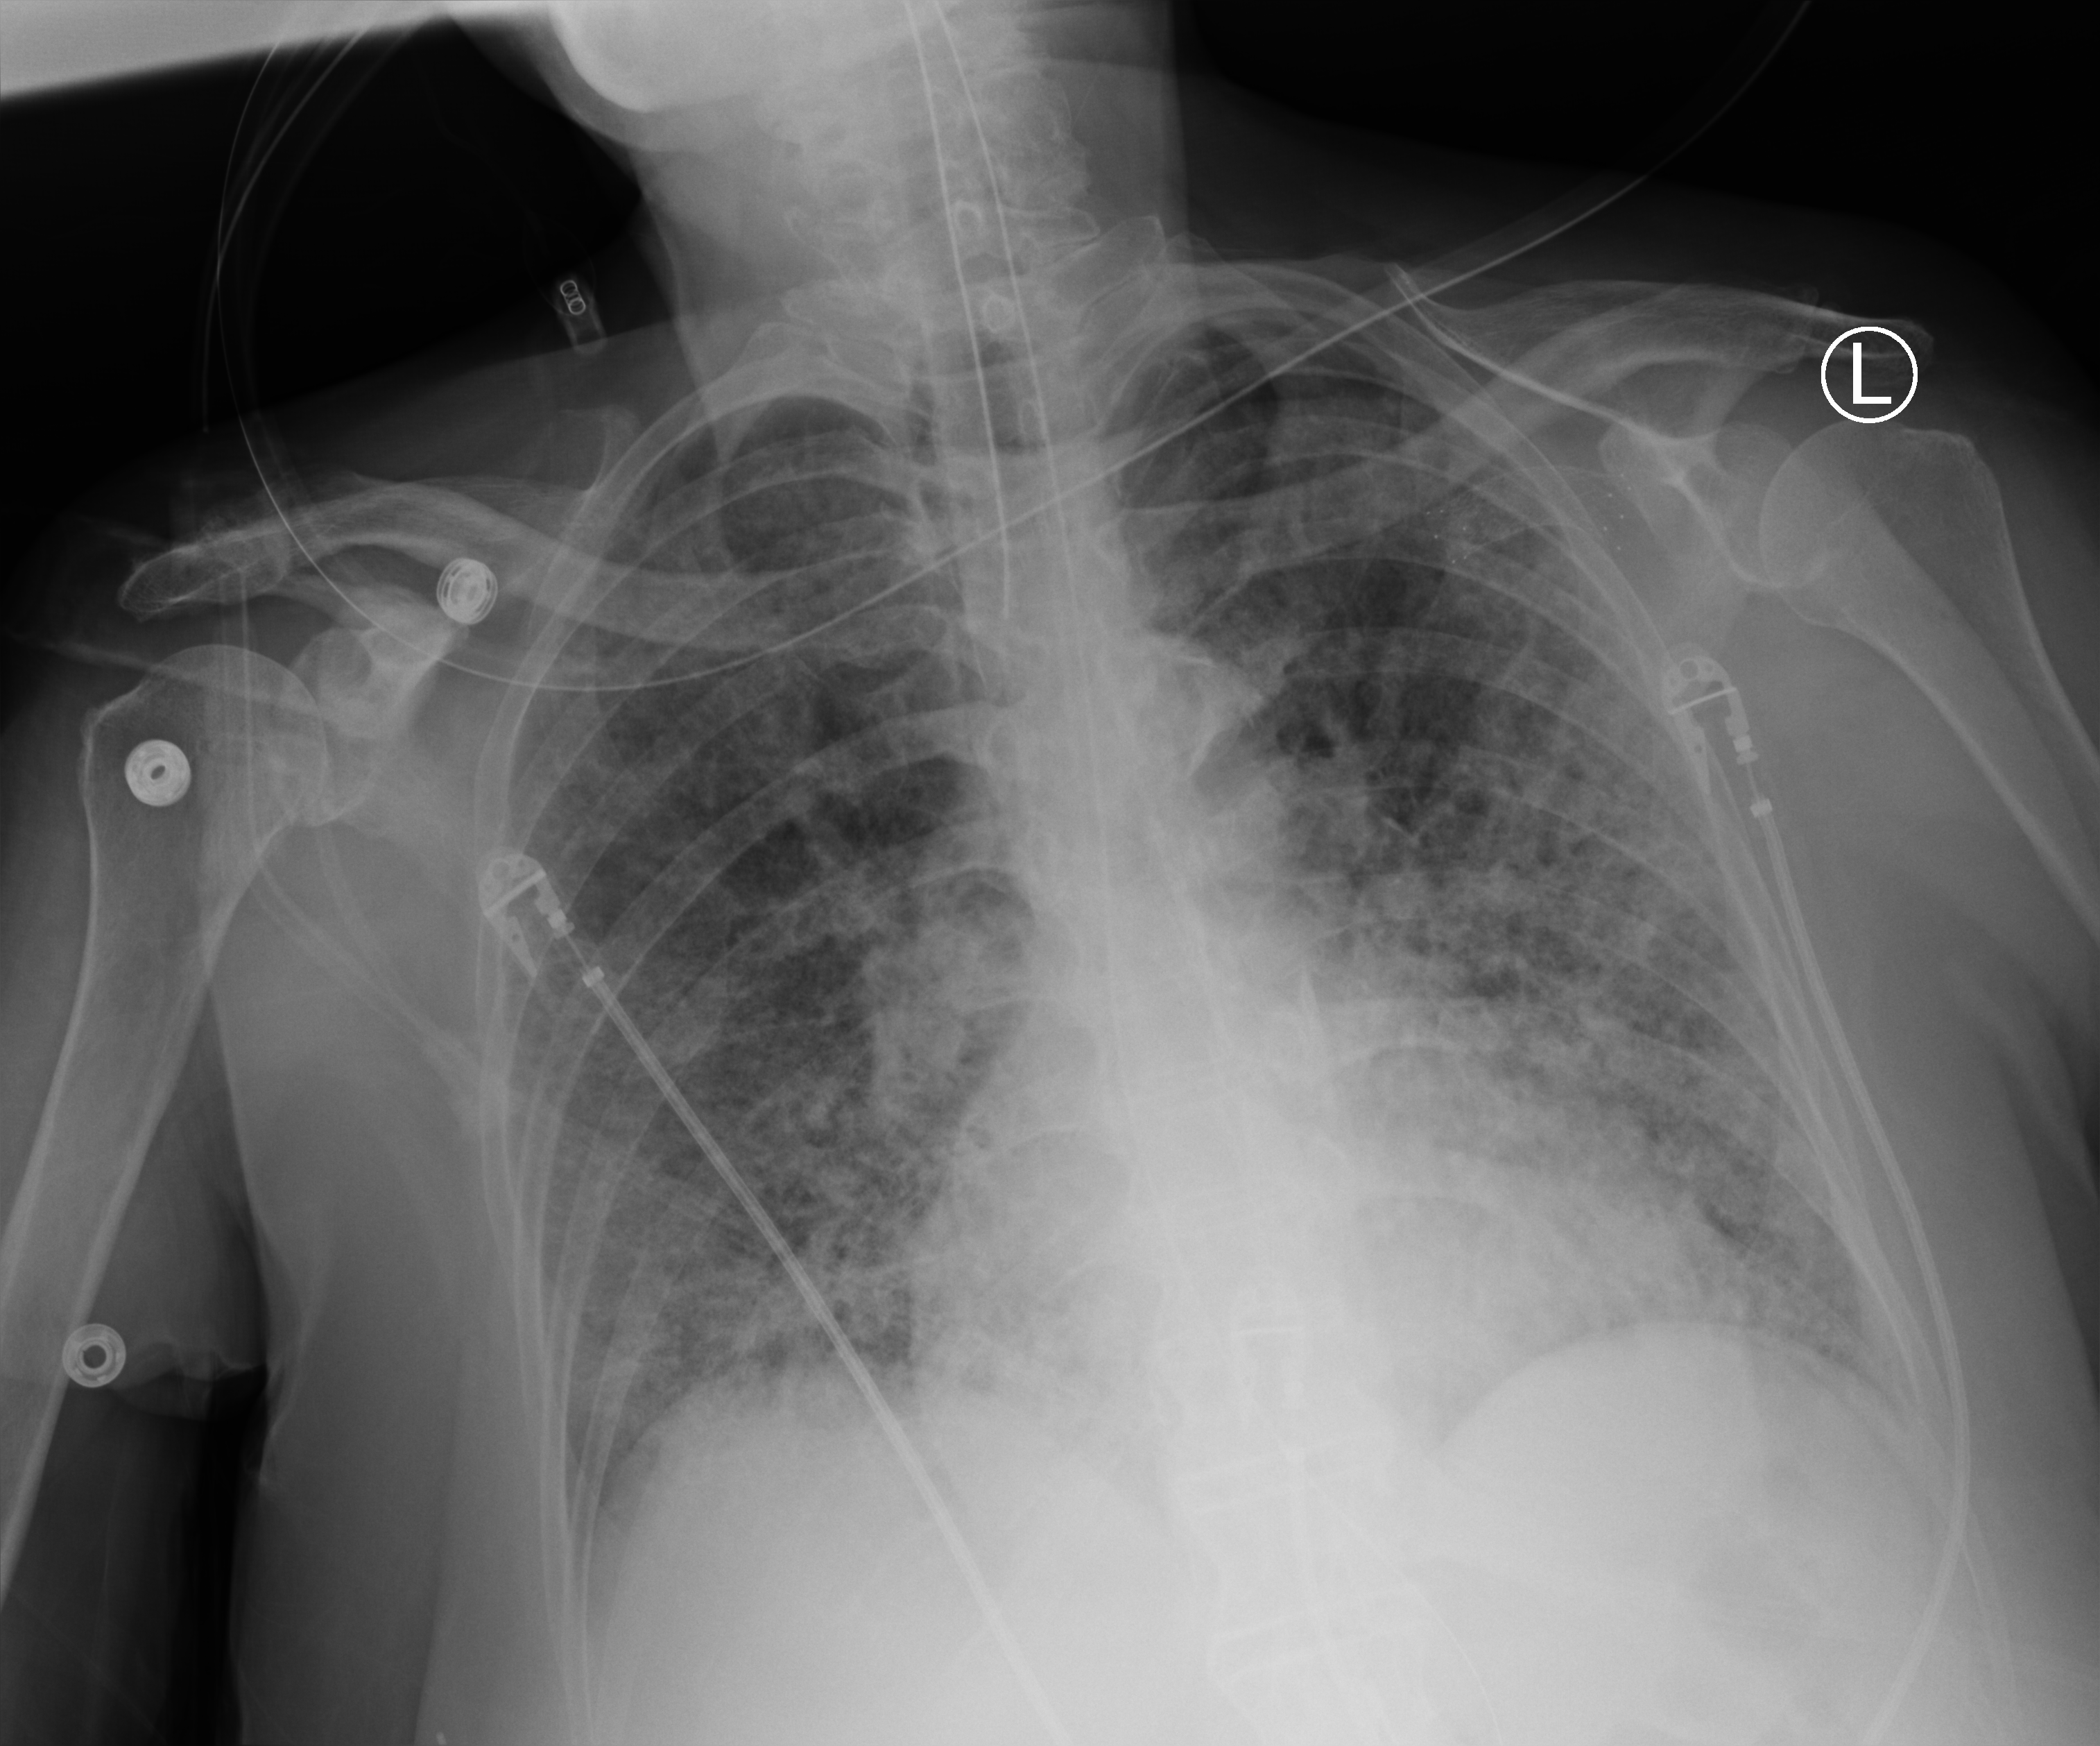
Chest X-ray, frontal view.
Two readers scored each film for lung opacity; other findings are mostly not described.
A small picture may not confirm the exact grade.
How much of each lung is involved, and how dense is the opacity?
Right lung: mixed opacity, mostly consolidation, involving over 75%. Left lung: mixed opacity, mostly consolidation, involving over 75%.